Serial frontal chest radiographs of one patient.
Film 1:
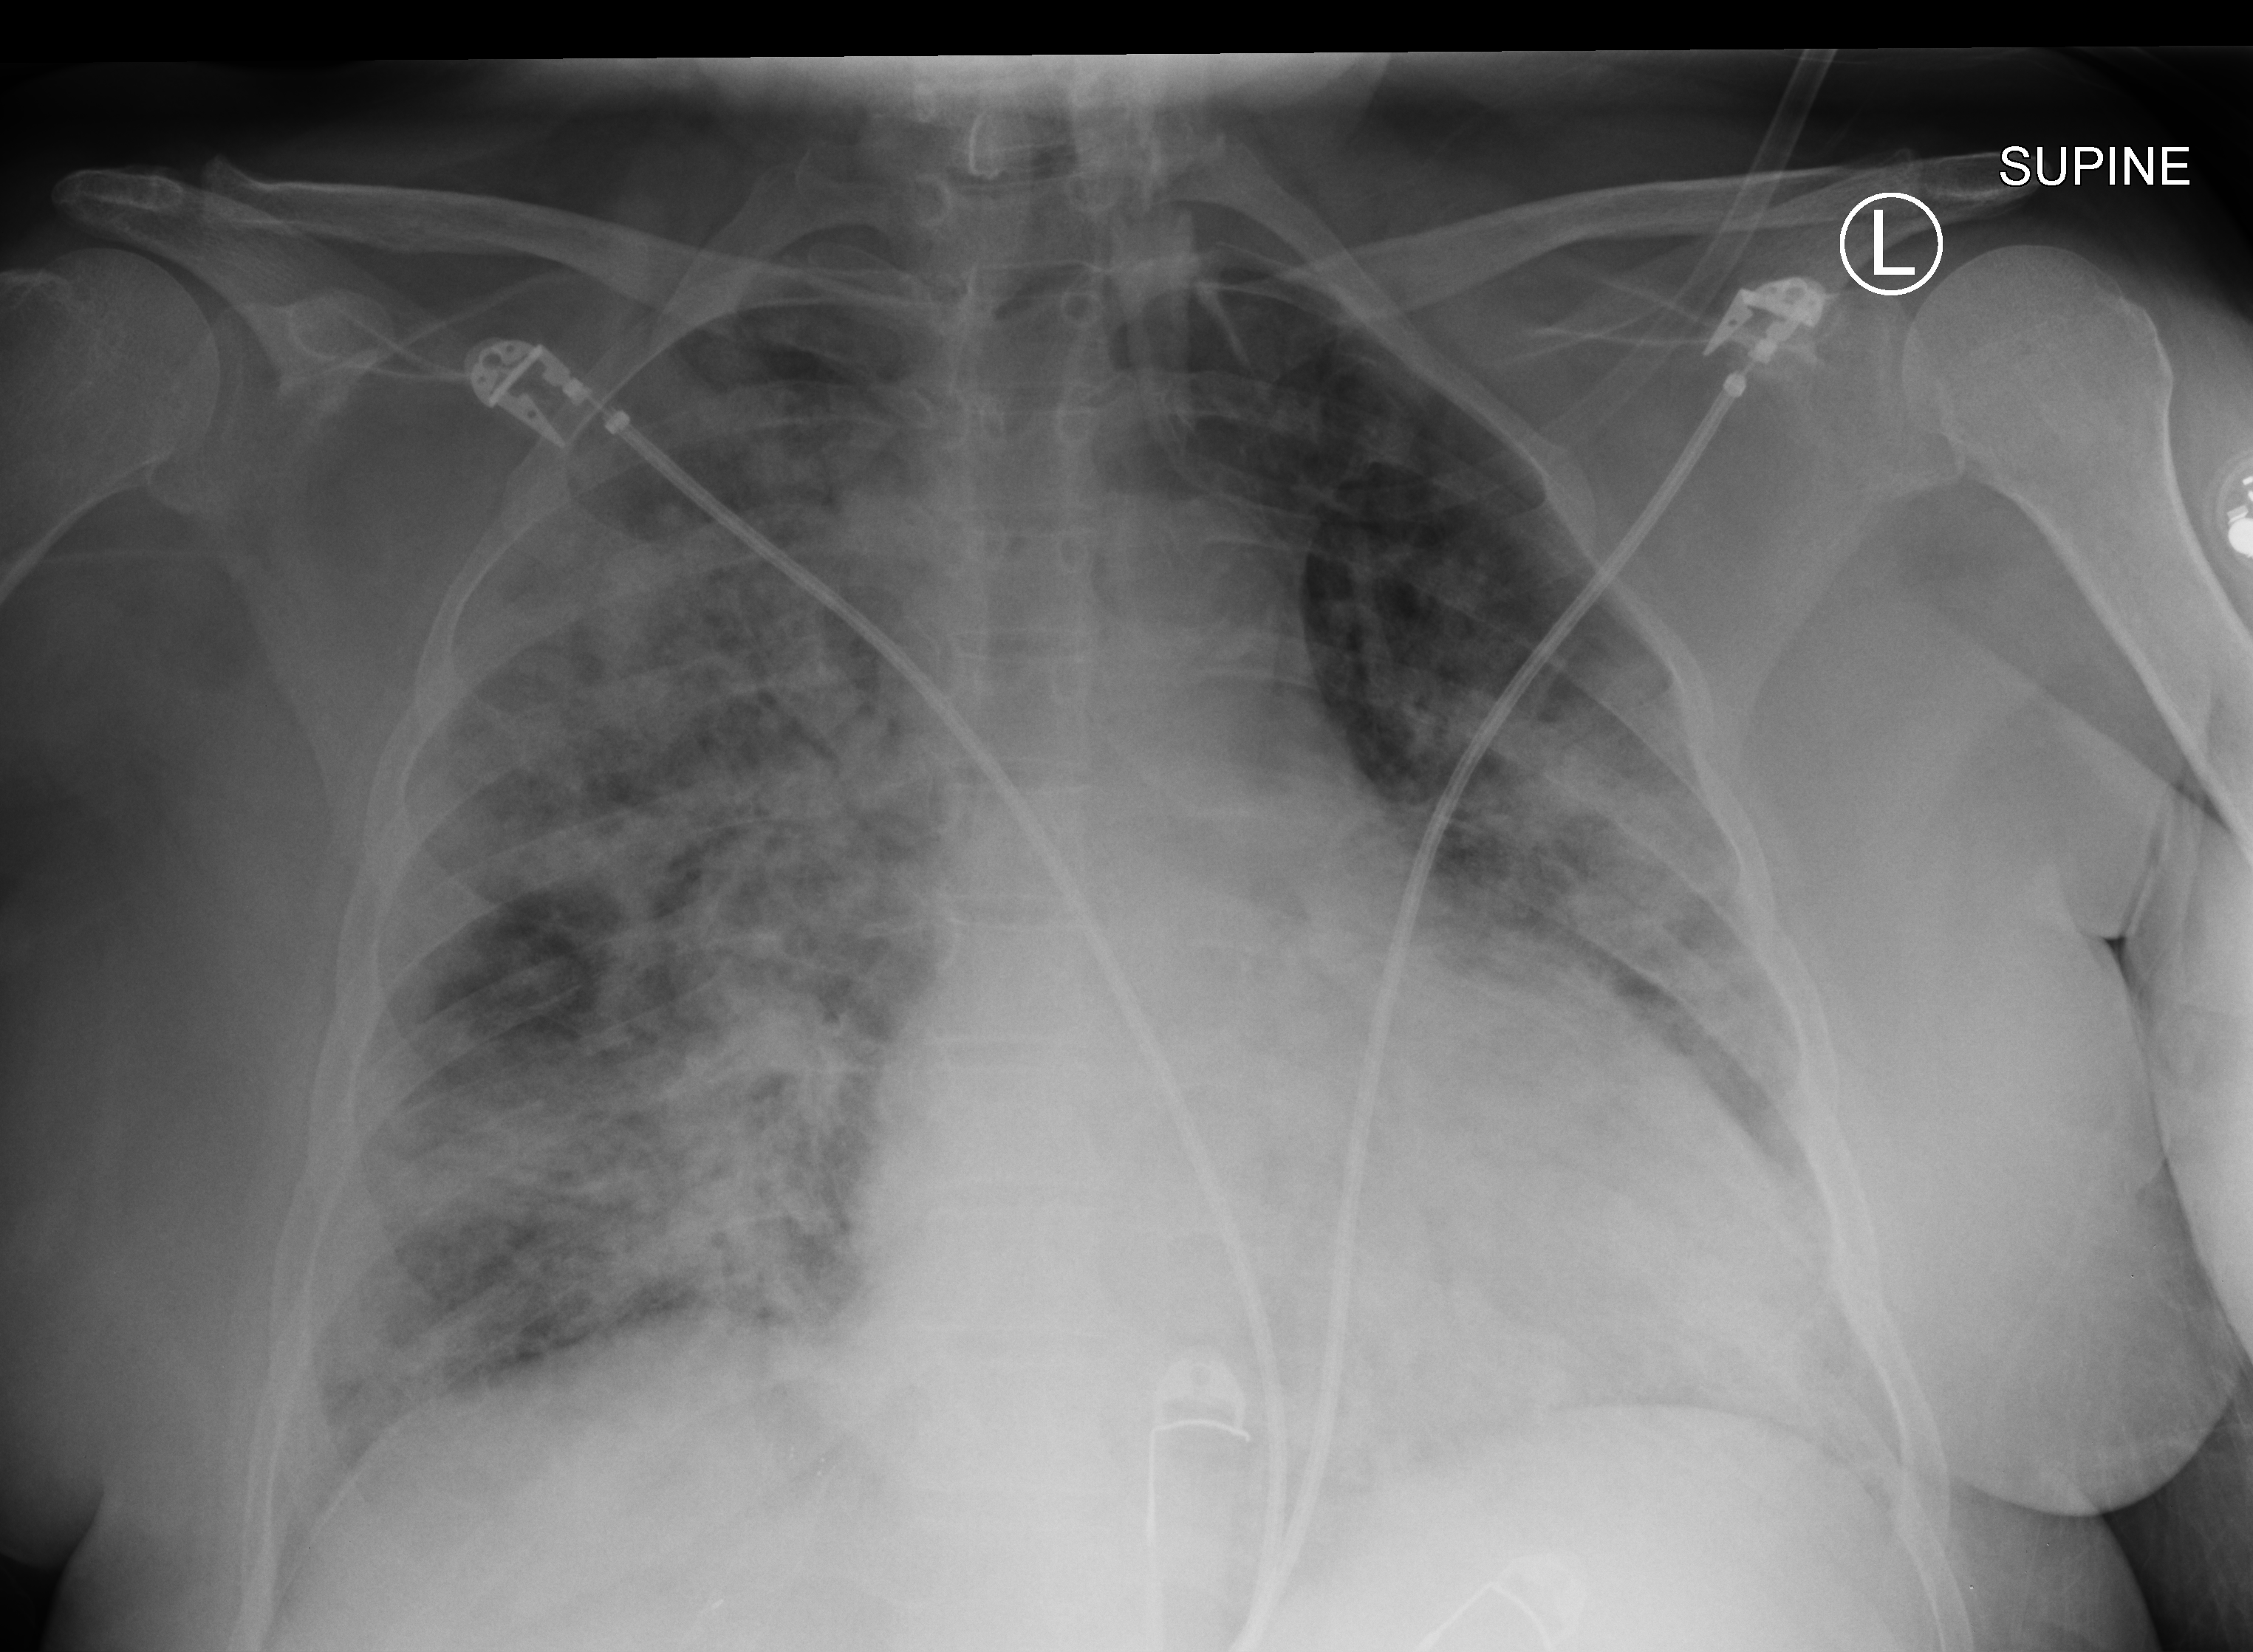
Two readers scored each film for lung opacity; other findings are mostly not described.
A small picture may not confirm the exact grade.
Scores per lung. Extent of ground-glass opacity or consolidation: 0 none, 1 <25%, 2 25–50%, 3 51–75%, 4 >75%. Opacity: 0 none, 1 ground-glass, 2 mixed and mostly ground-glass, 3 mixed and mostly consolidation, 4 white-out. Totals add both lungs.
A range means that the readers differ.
Right lung extent 4, opacity 3; left lung extent 3–4, opacity 2. Mean totals: extent 7.5 of 8, opacity 5 of 8.
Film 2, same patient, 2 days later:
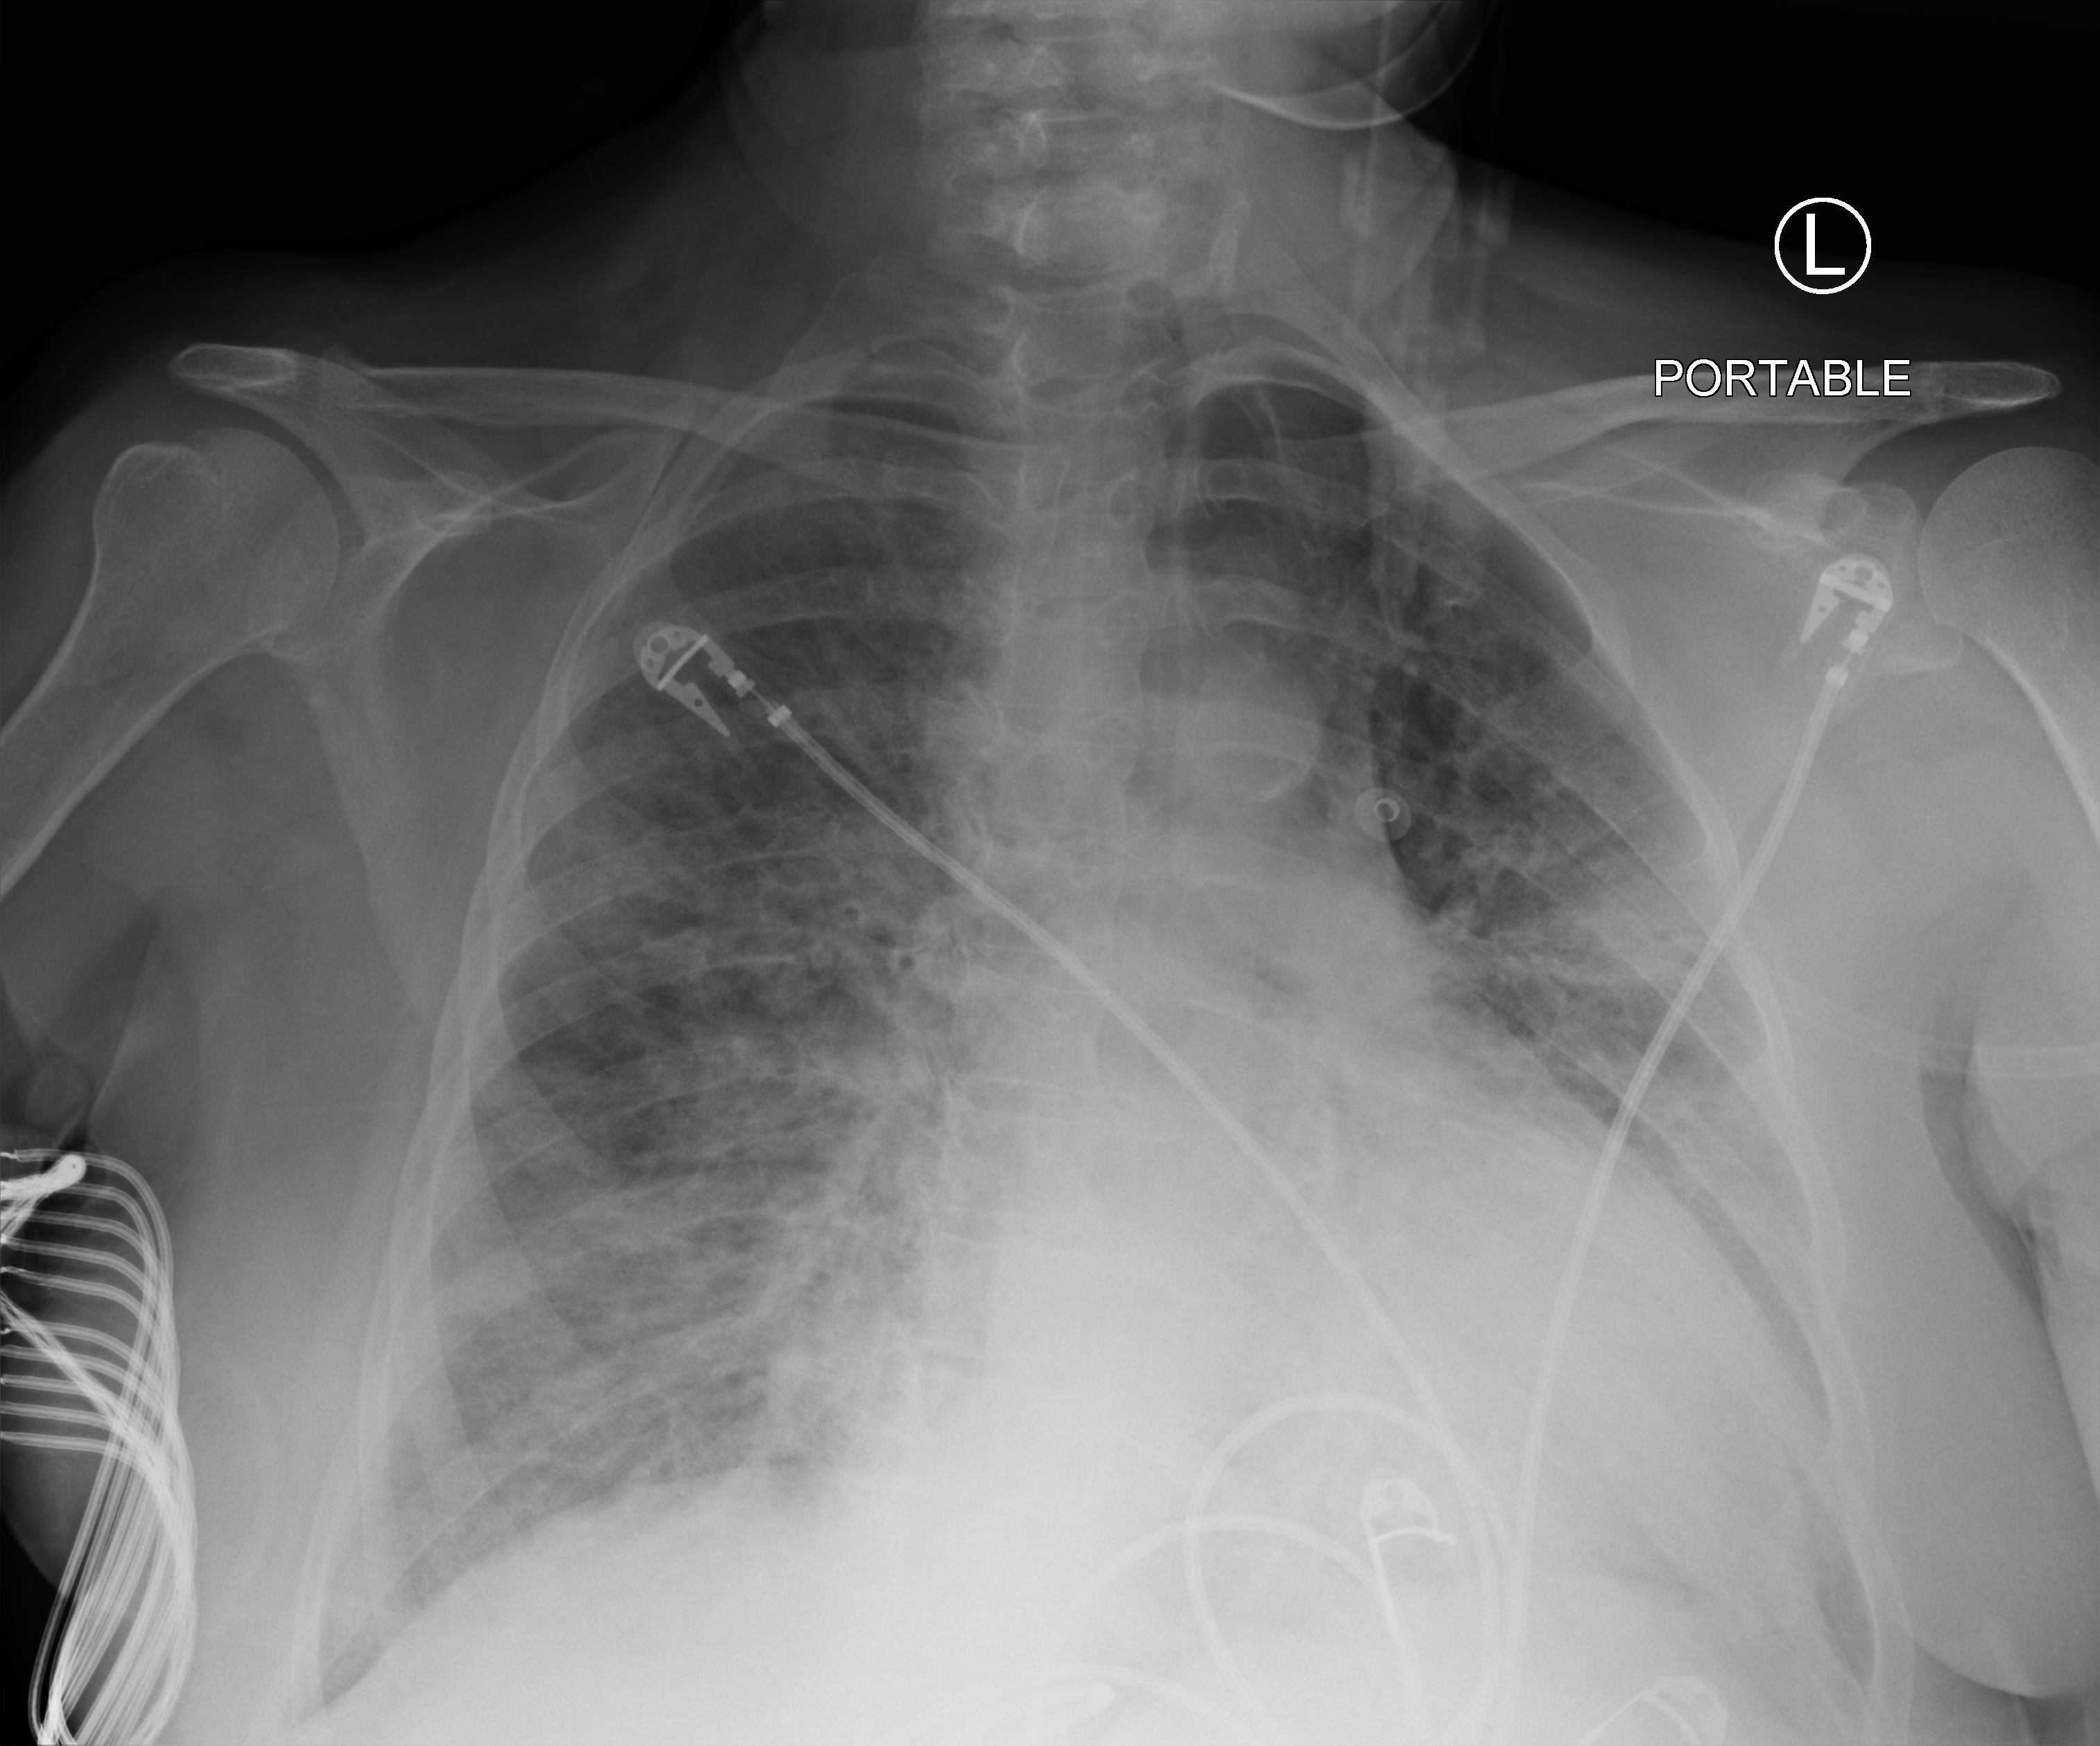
Right lung extent 4, opacity 1; left lung extent 3, opacity 2. Mean totals: extent 7 of 8, opacity 3 of 8.
From the first film to the last, mean total extent fell from 7.5 to 7 of 8.